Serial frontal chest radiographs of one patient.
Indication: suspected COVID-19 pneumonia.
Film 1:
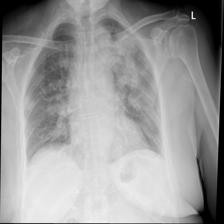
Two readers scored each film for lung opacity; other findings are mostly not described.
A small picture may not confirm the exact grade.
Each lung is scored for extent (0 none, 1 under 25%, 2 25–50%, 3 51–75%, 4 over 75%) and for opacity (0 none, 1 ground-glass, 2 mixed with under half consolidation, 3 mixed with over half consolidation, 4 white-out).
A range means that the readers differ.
Right lung extent 2, opacity 2; left lung extent 3–4, opacity 2–3. Mean totals: extent 5.5 of 8, opacity 4.5 of 8.
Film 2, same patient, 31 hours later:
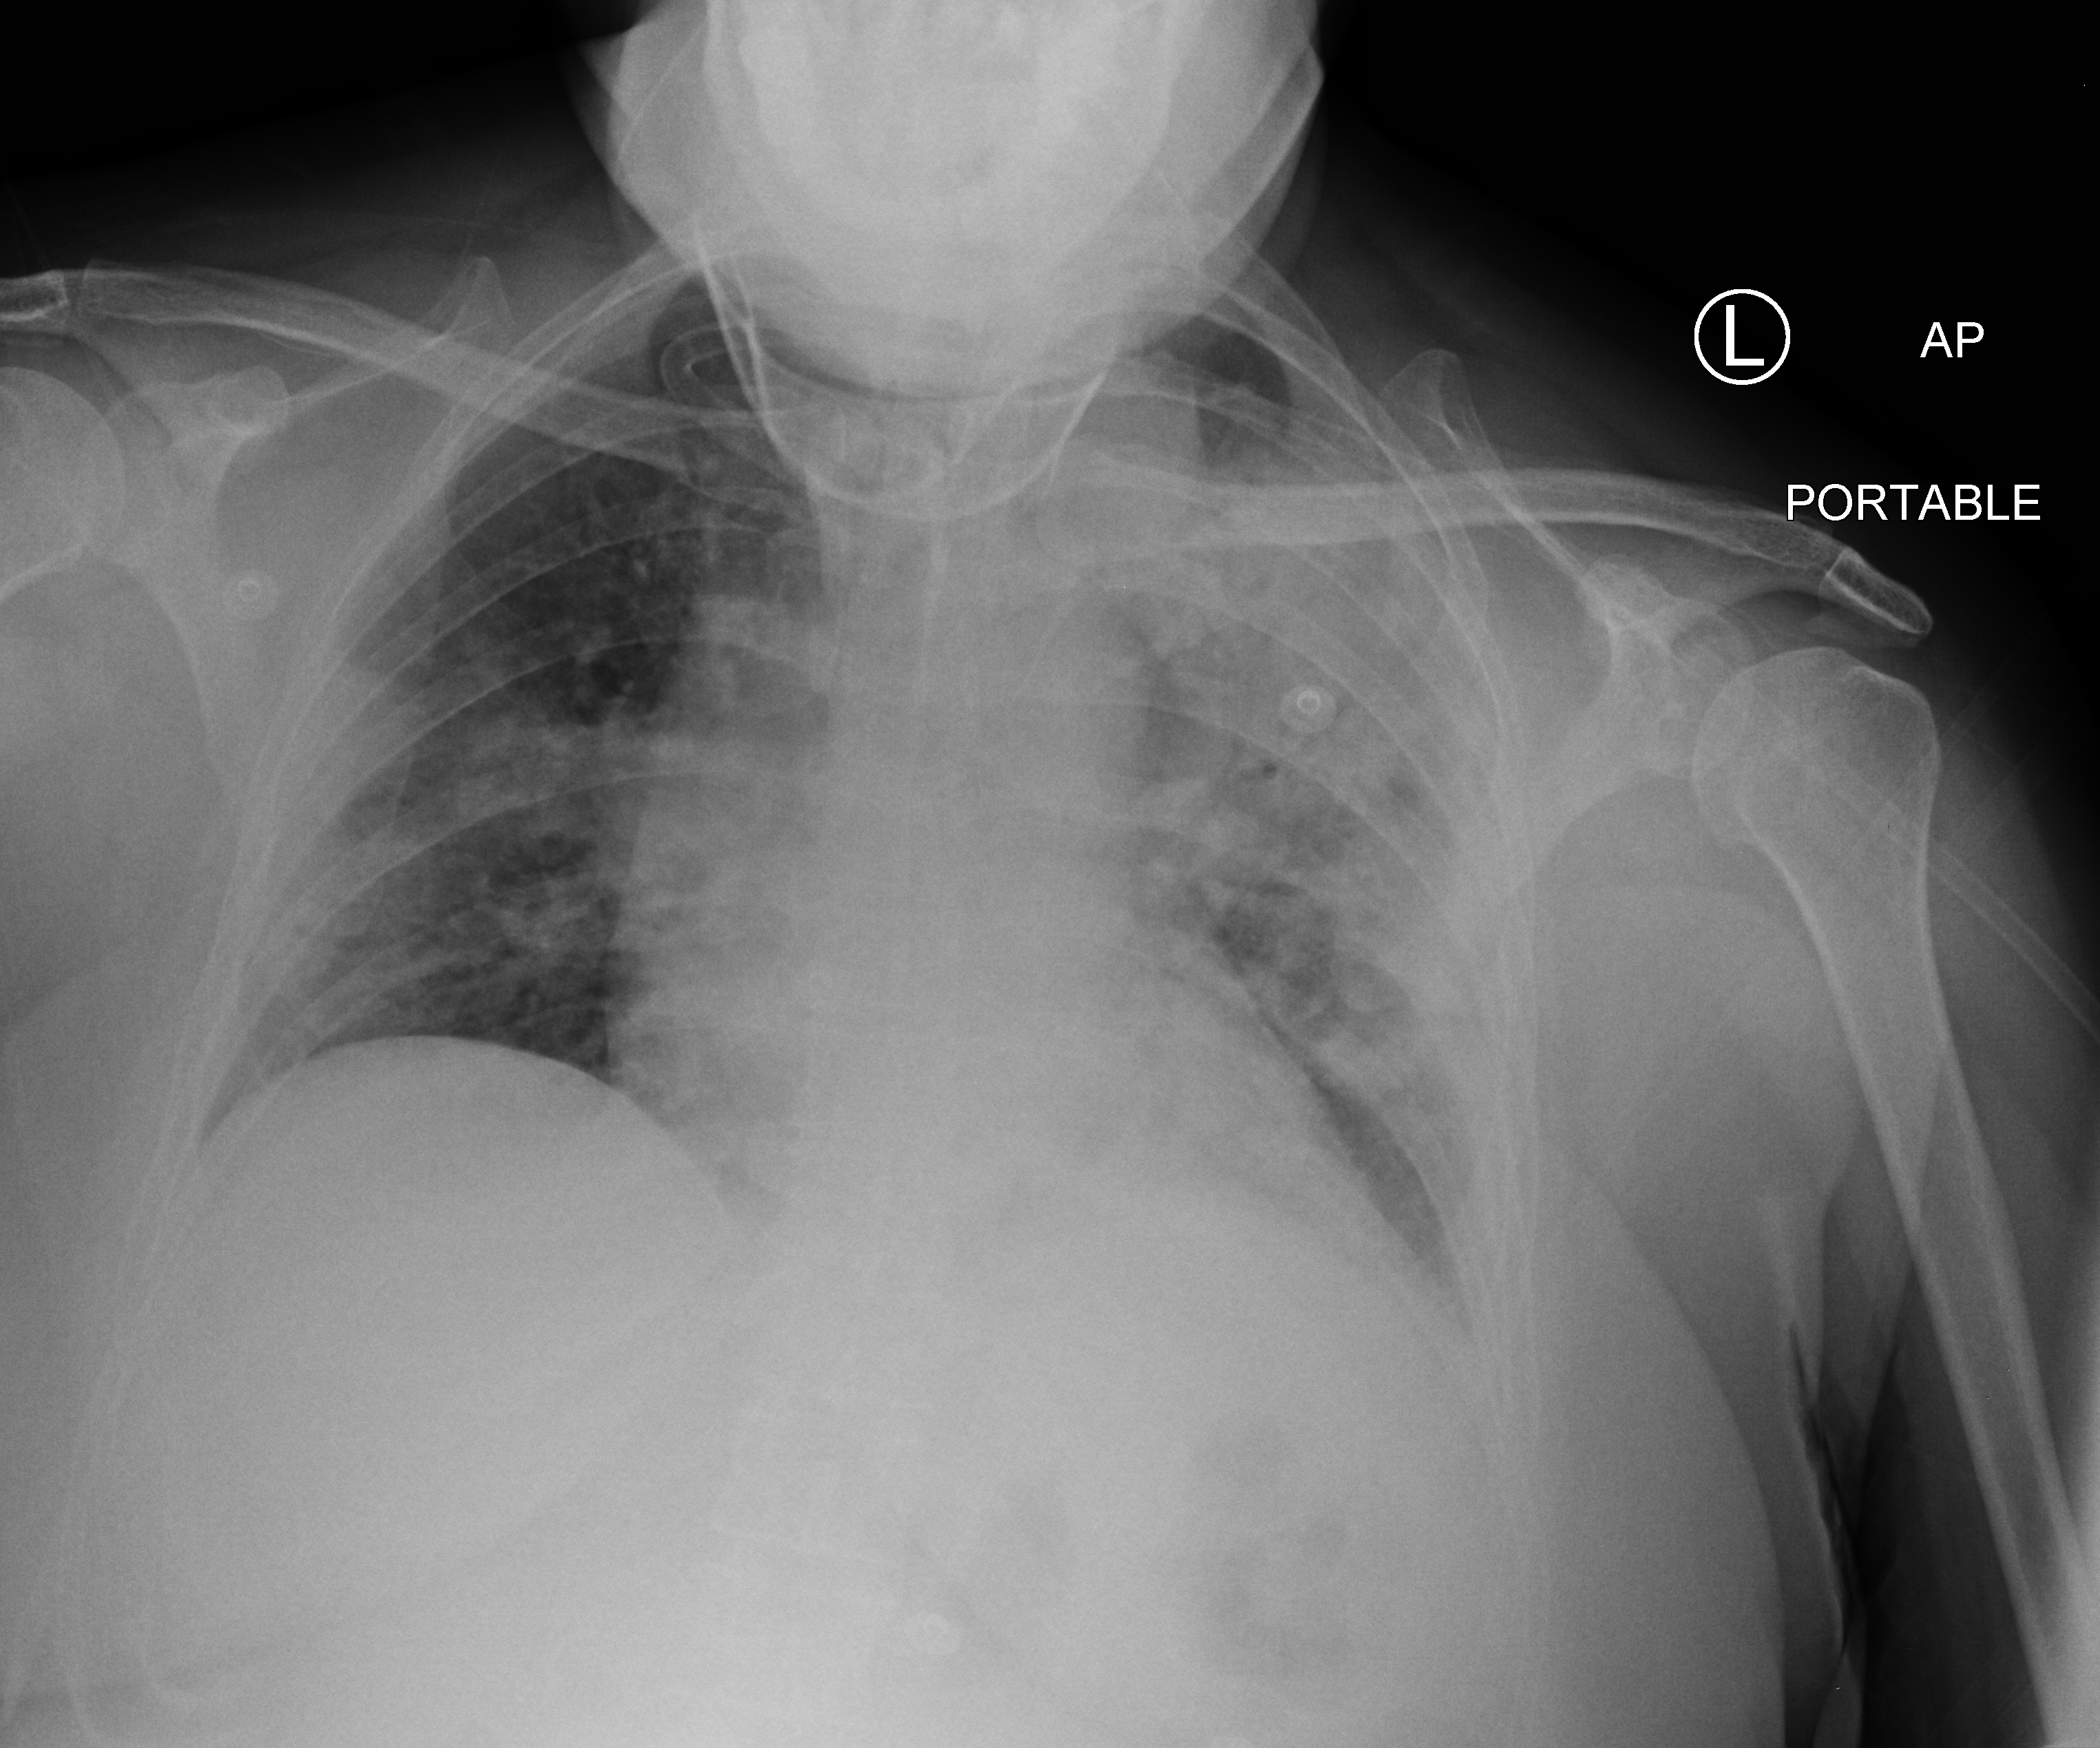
Right lung extent 2–3, opacity 2; left lung extent 4, opacity 3. Mean totals: extent 6.5 of 8, opacity 5 of 8.
From the first film to the last, mean total extent rose from 5.5 to 6.5 of 8.